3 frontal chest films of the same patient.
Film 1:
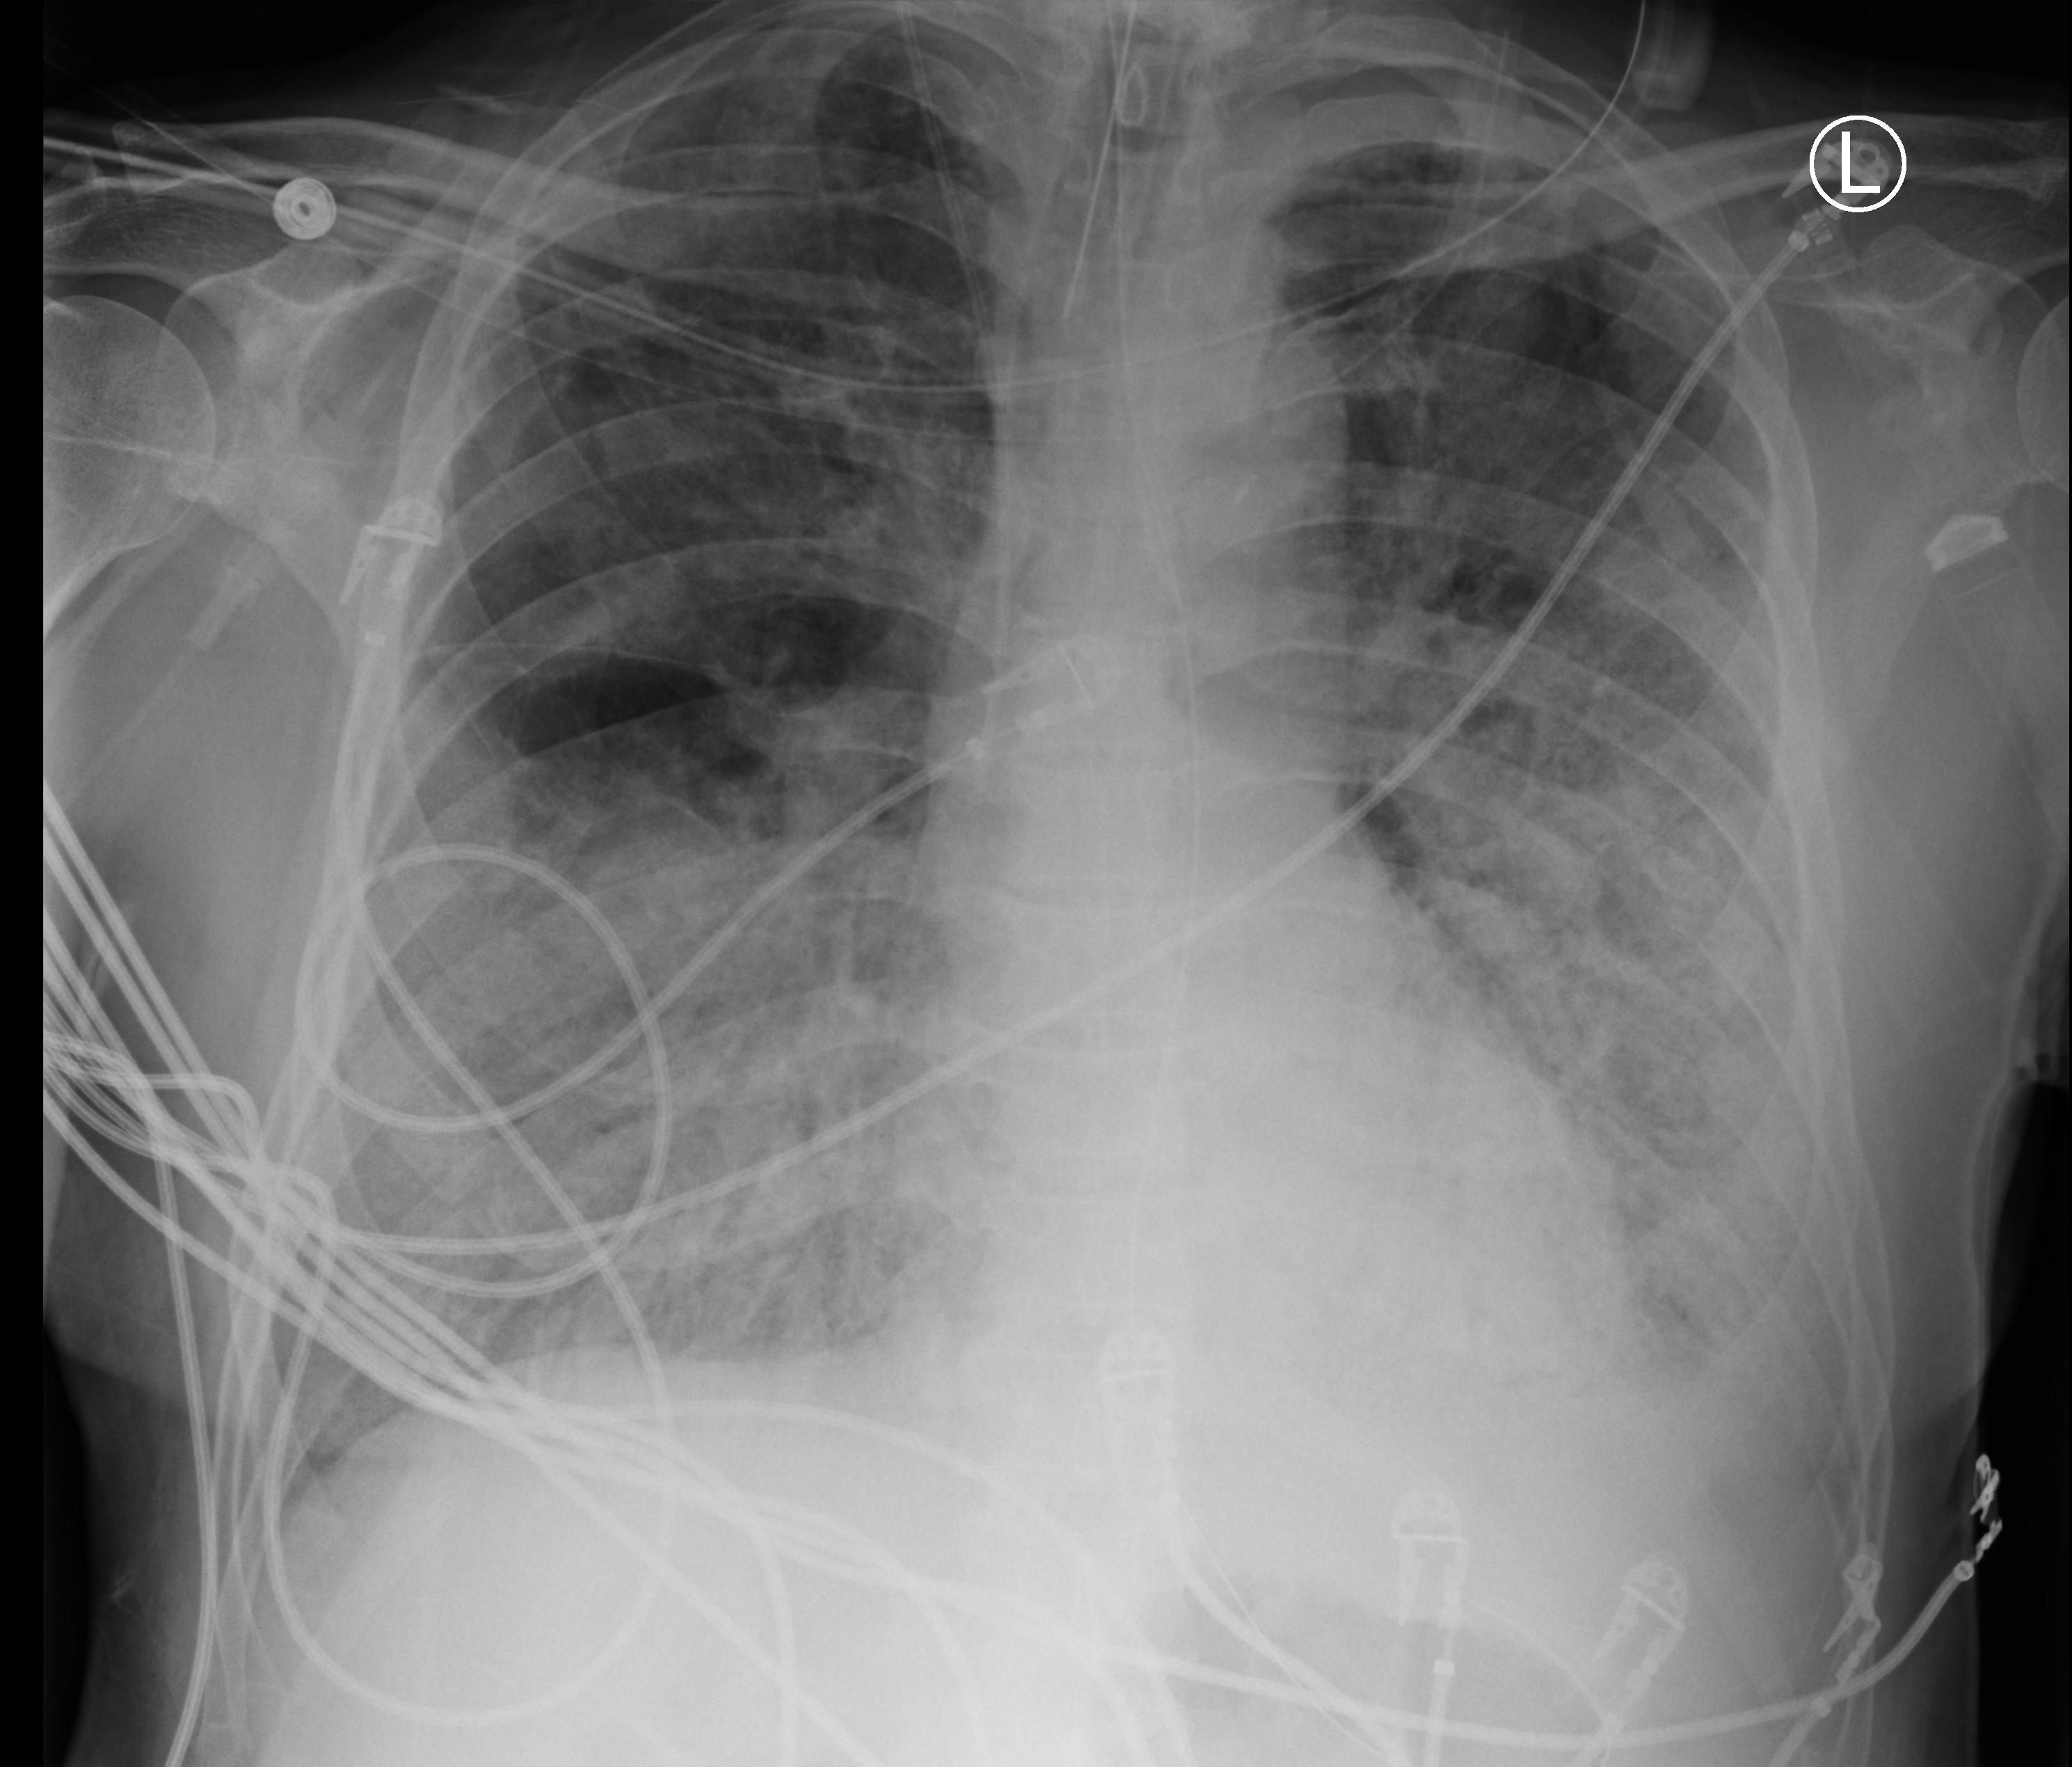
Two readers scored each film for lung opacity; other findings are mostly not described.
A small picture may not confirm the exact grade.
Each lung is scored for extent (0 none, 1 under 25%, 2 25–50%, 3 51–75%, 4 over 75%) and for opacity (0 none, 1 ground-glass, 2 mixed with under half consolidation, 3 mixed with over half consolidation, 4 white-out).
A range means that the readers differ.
Right lung extent 3–4, opacity 3; left lung extent 3–4, opacity 3. Mean totals: extent 7 of 8, opacity 6 of 8.
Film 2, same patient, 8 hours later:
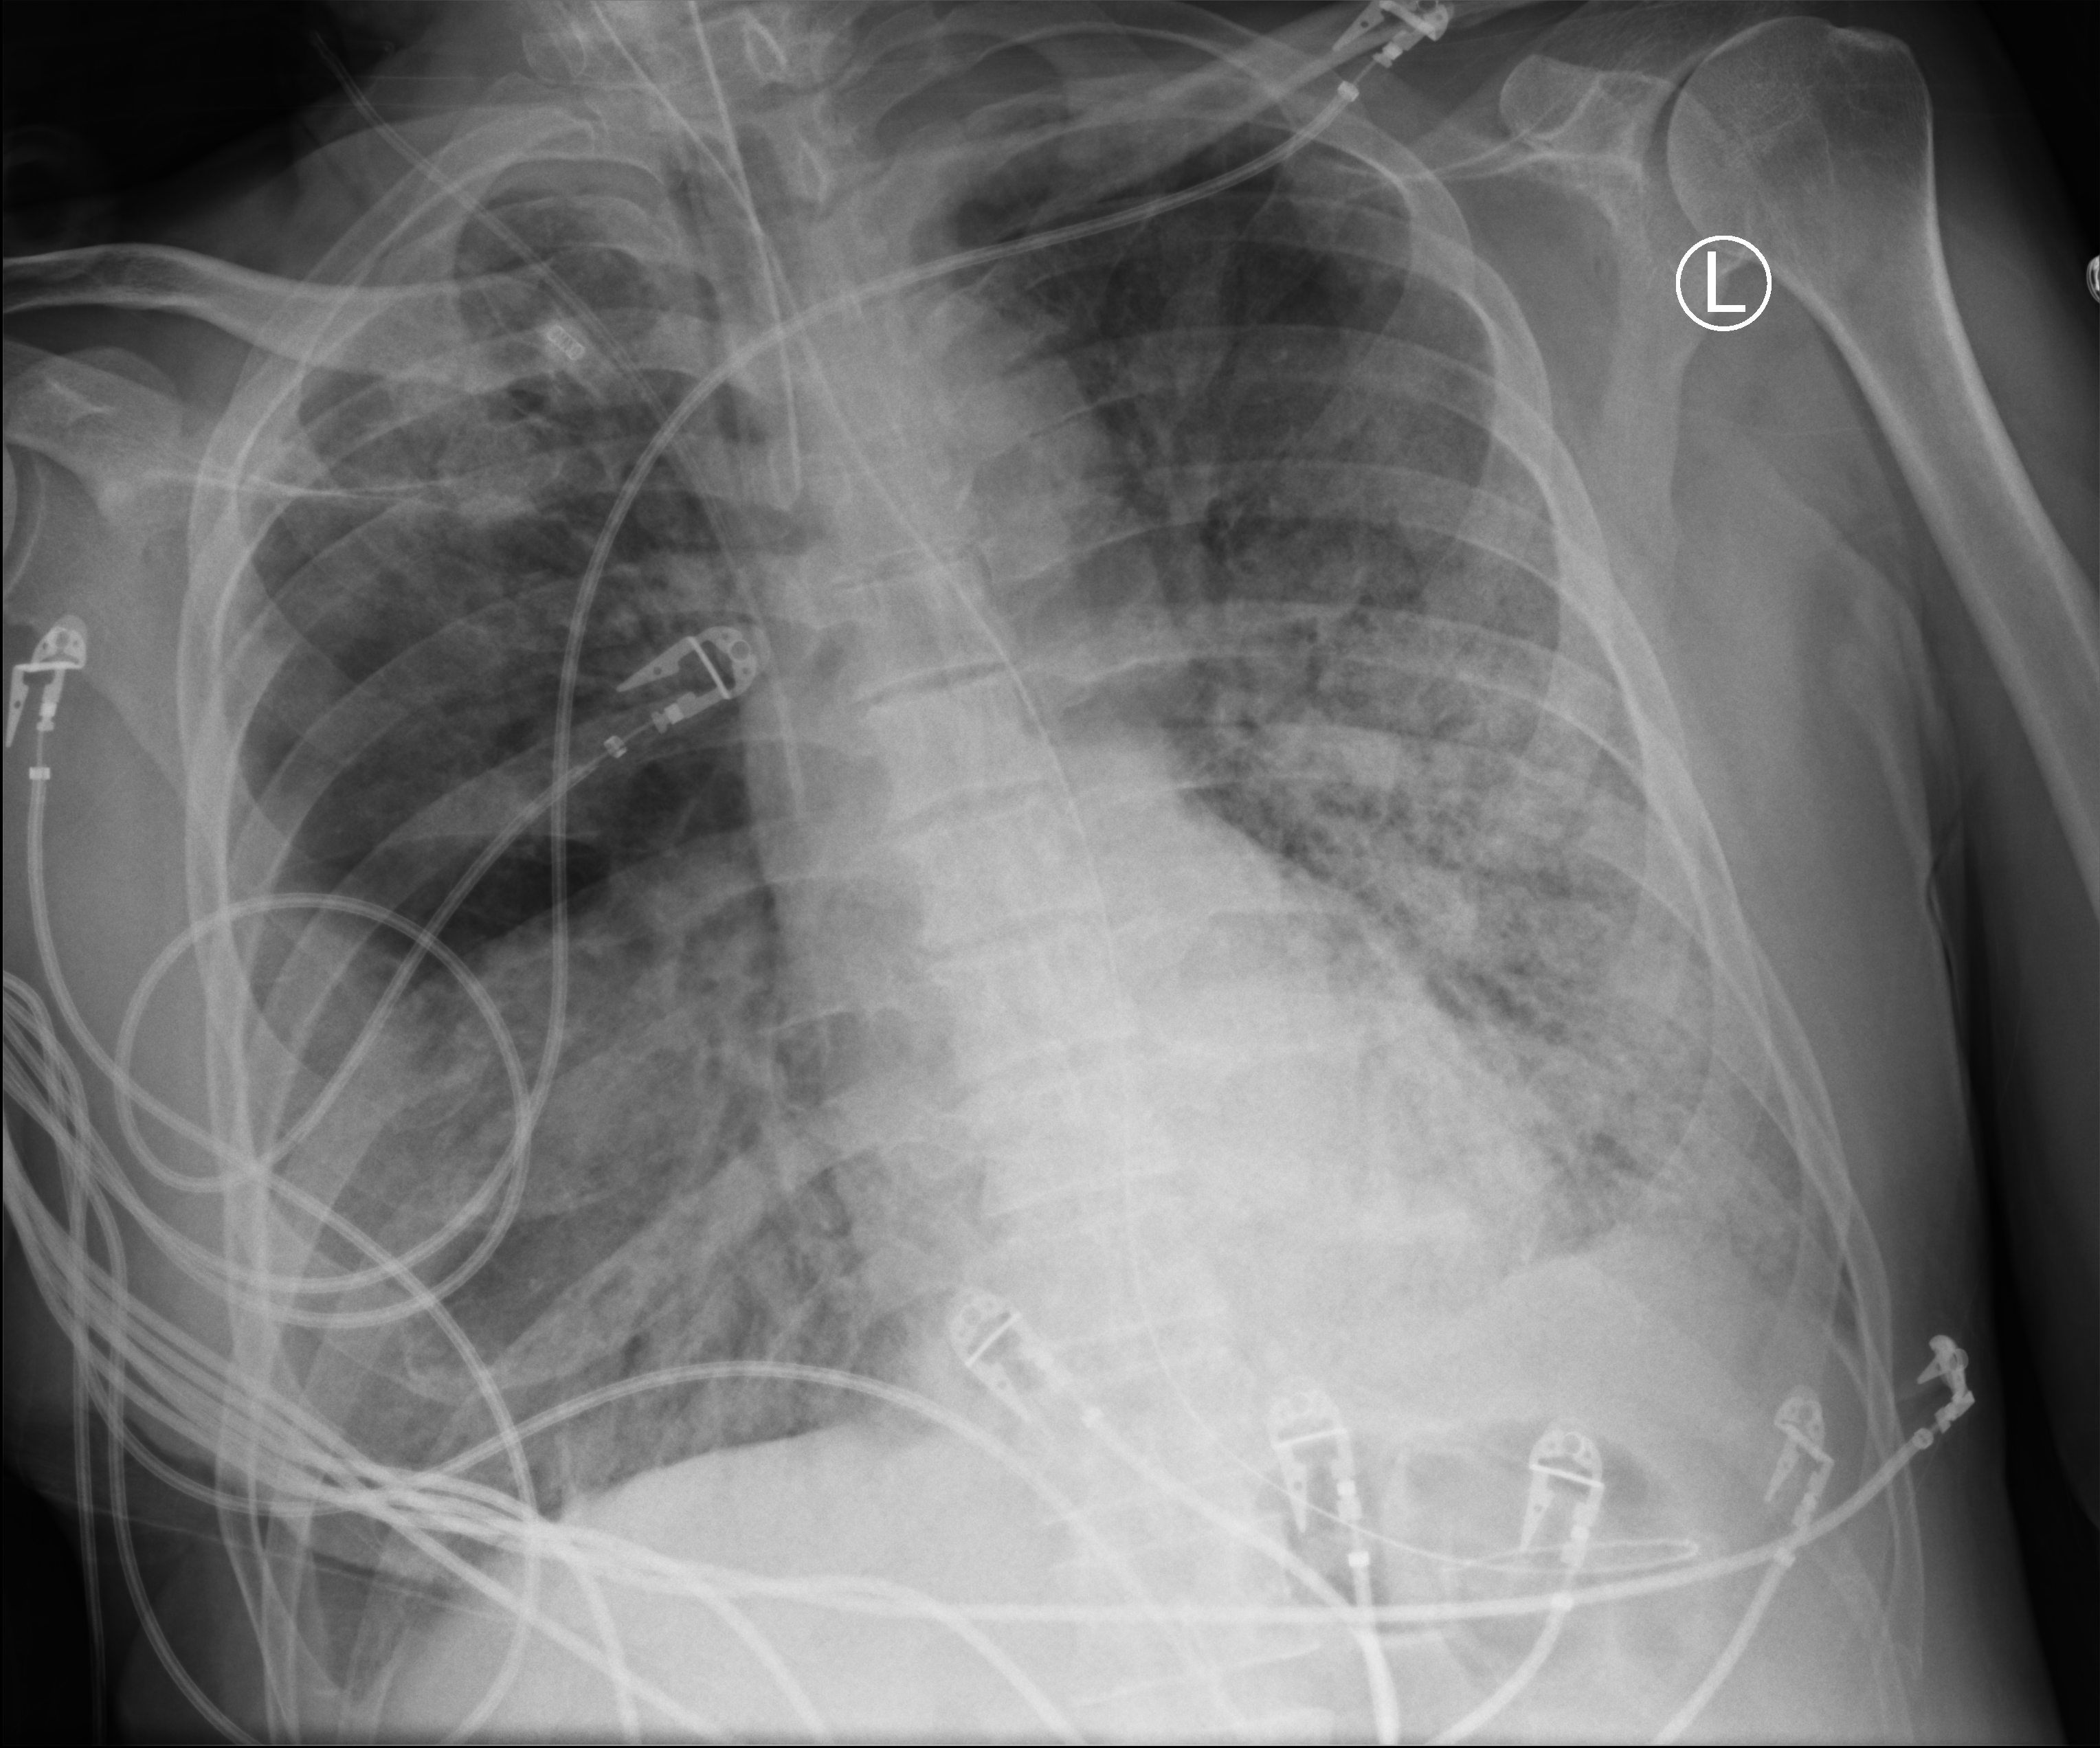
Right lung extent 3–4, opacity 2; left lung extent 3–4, opacity 2. Mean totals: extent 7 of 8, opacity 4 of 8.
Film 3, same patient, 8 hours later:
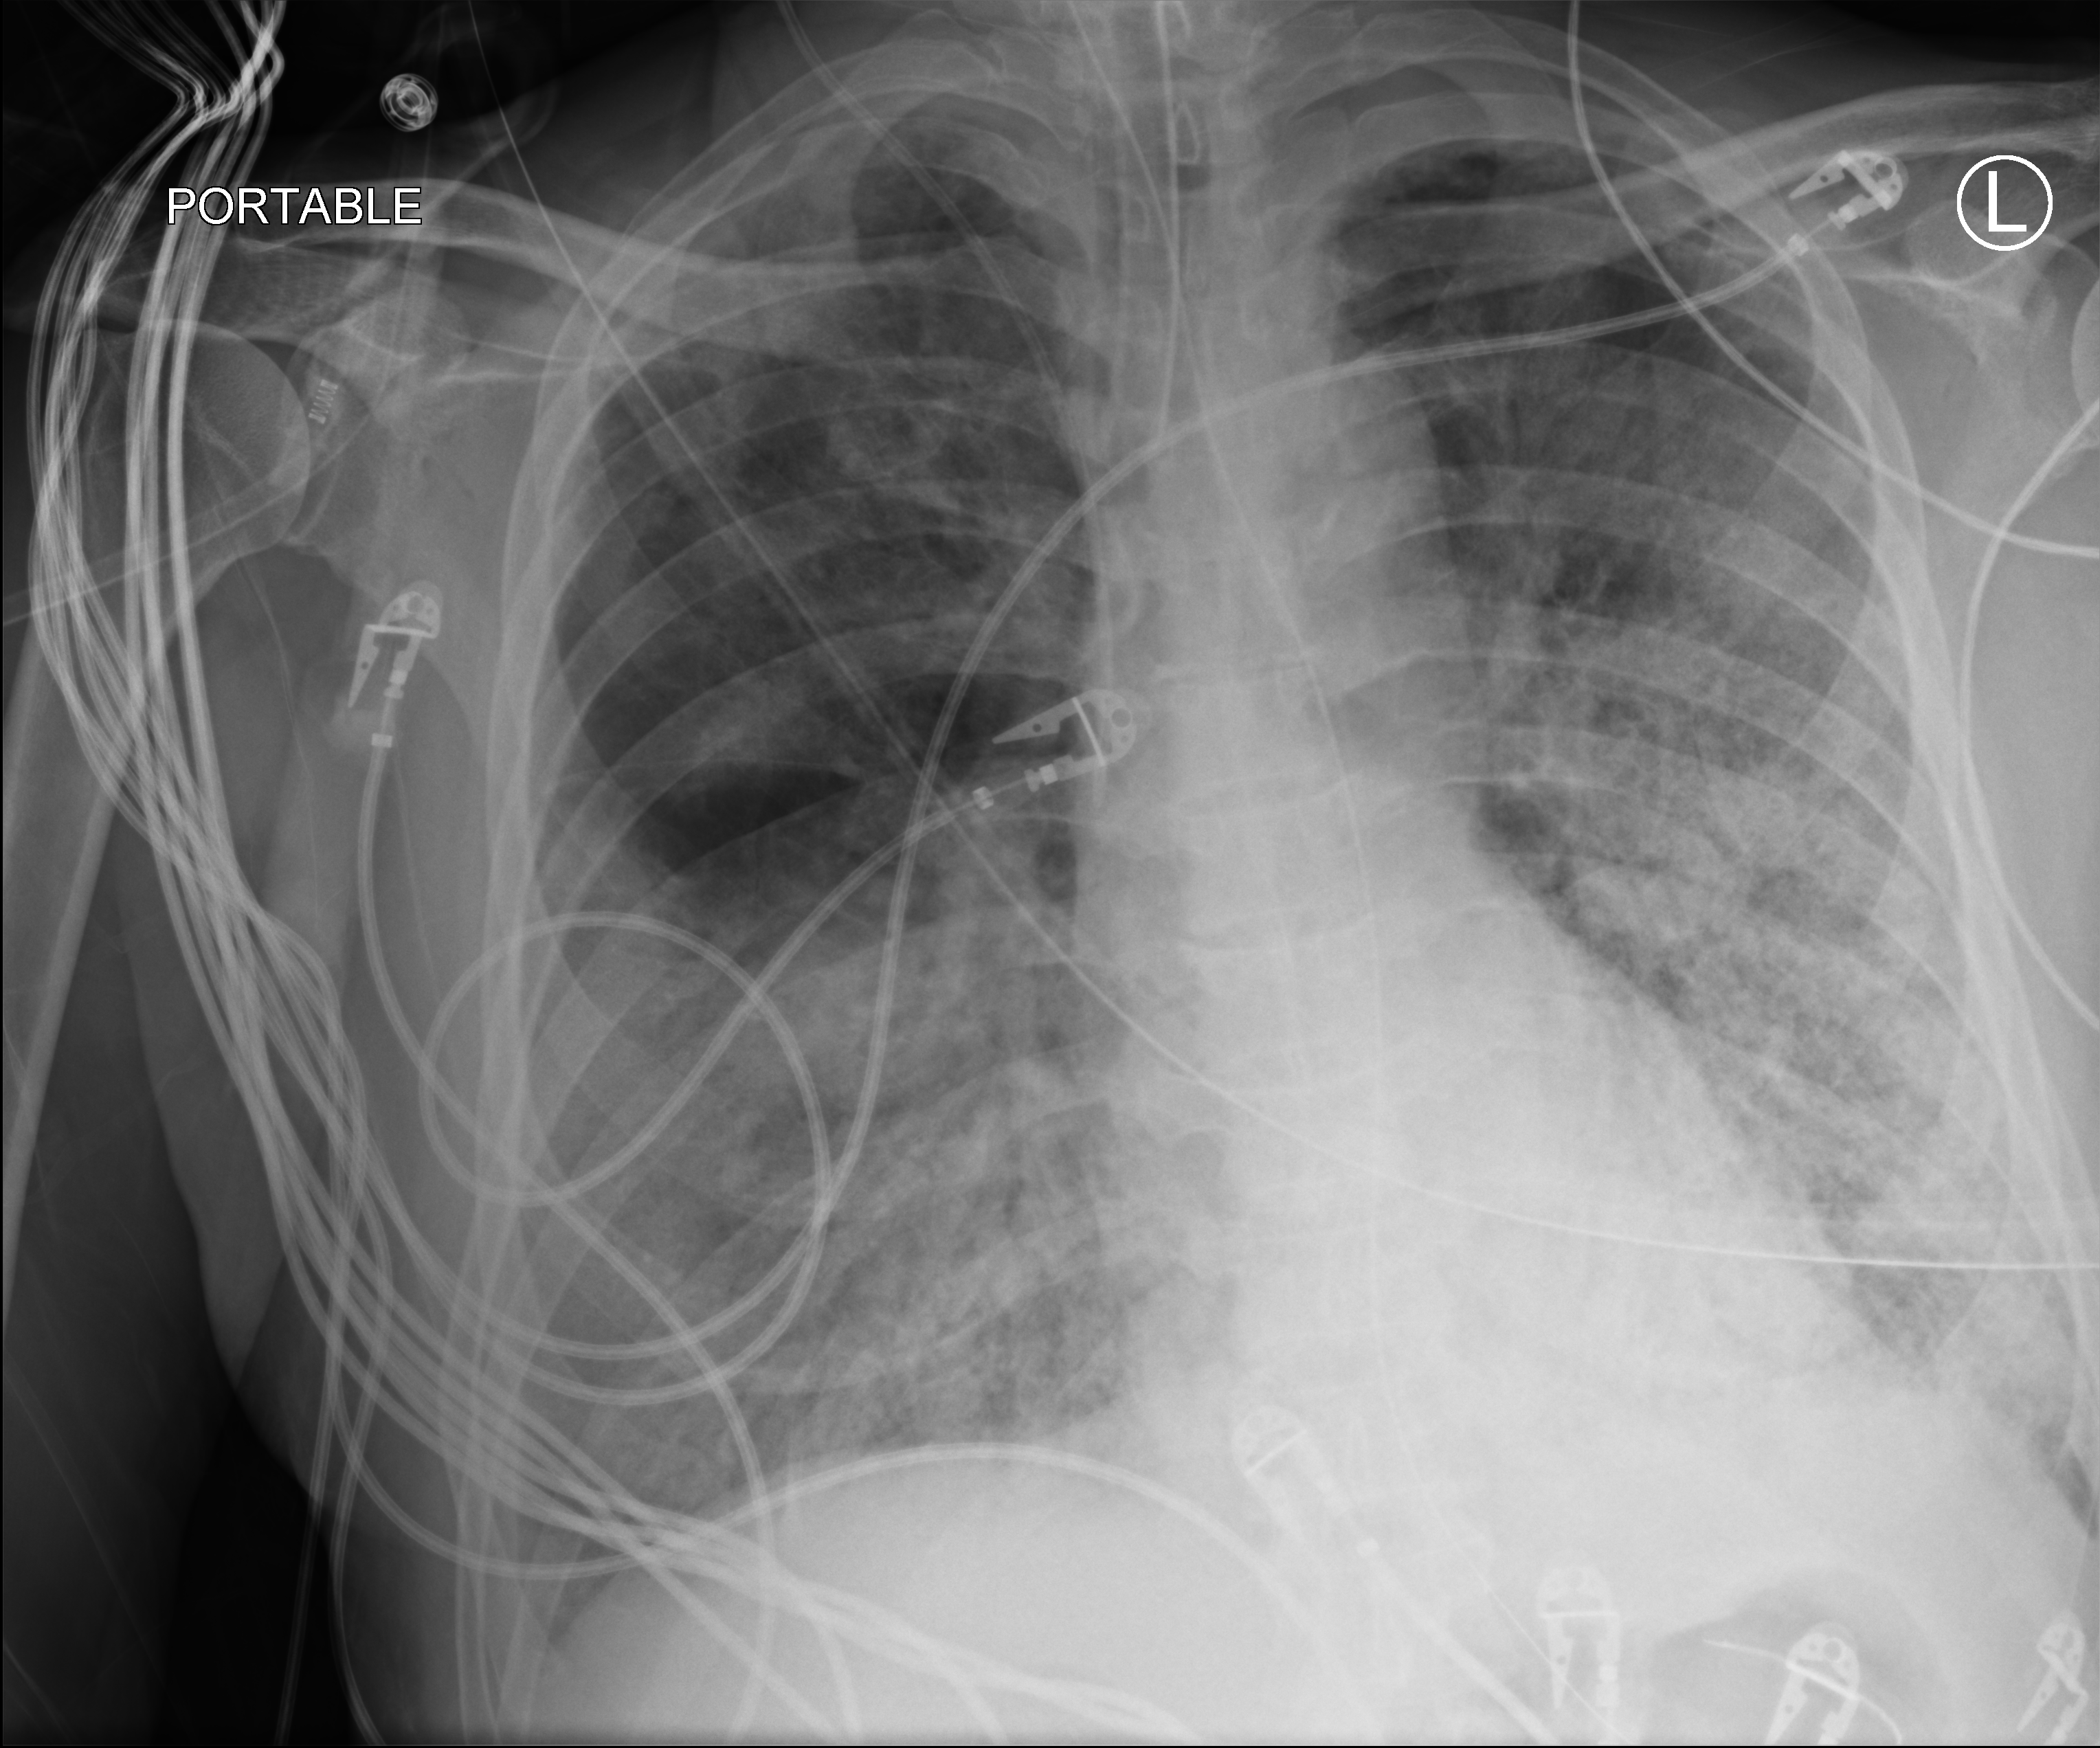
Right lung extent 3–4, opacity 2; left lung extent 3–4, opacity 3. Mean totals: extent 7 of 8, opacity 5 of 8.
Mean total extent is 7 of 8 on both the first and the last film.